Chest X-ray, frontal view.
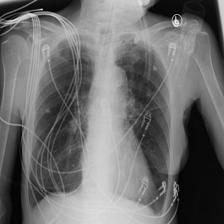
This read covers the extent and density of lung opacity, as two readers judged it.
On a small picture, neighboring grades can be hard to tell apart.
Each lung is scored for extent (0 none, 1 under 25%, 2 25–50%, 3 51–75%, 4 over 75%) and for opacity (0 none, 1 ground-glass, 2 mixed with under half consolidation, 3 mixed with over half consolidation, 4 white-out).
Reader 1: extent right 0, left 0 (total 0); opacity right 0, left 0 (total 0).
Reader 2: extent right 0, left 0 (total 0); opacity right 0, left 0 (total 0).